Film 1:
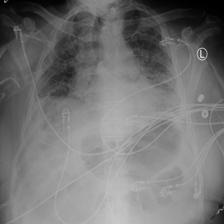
Frontal chest radiograph.
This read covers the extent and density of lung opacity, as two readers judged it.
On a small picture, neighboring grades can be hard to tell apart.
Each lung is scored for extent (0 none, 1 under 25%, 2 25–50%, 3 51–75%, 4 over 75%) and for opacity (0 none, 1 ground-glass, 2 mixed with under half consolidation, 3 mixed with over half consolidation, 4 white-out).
Reader 1: extent right 3, left 3 (total 6); opacity right 1, left 1 (total 2).
Reader 2: extent right 3, left 2 (total 5); opacity right 1, left 2 (total 3).
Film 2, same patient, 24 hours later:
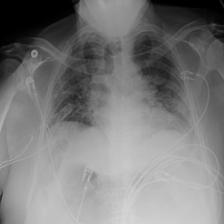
Reader 1: extent right 3, left 3 (total 6); opacity right 1, left 1 (total 2).
Reader 2: extent right 3, left 2 (total 5); opacity right 1, left 2 (total 3).
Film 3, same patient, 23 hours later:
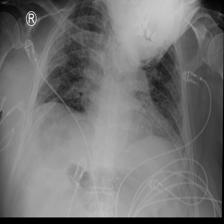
Reader 1: extent right 3, left 2 (total 5); opacity right 1, left 1 (total 2).
Reader 2: extent right 3, left 1 (total 4); opacity right 1, left 1 (total 2).
Mean total extent fell from 5.5 of 8 on the first film to 4.5 on the last.